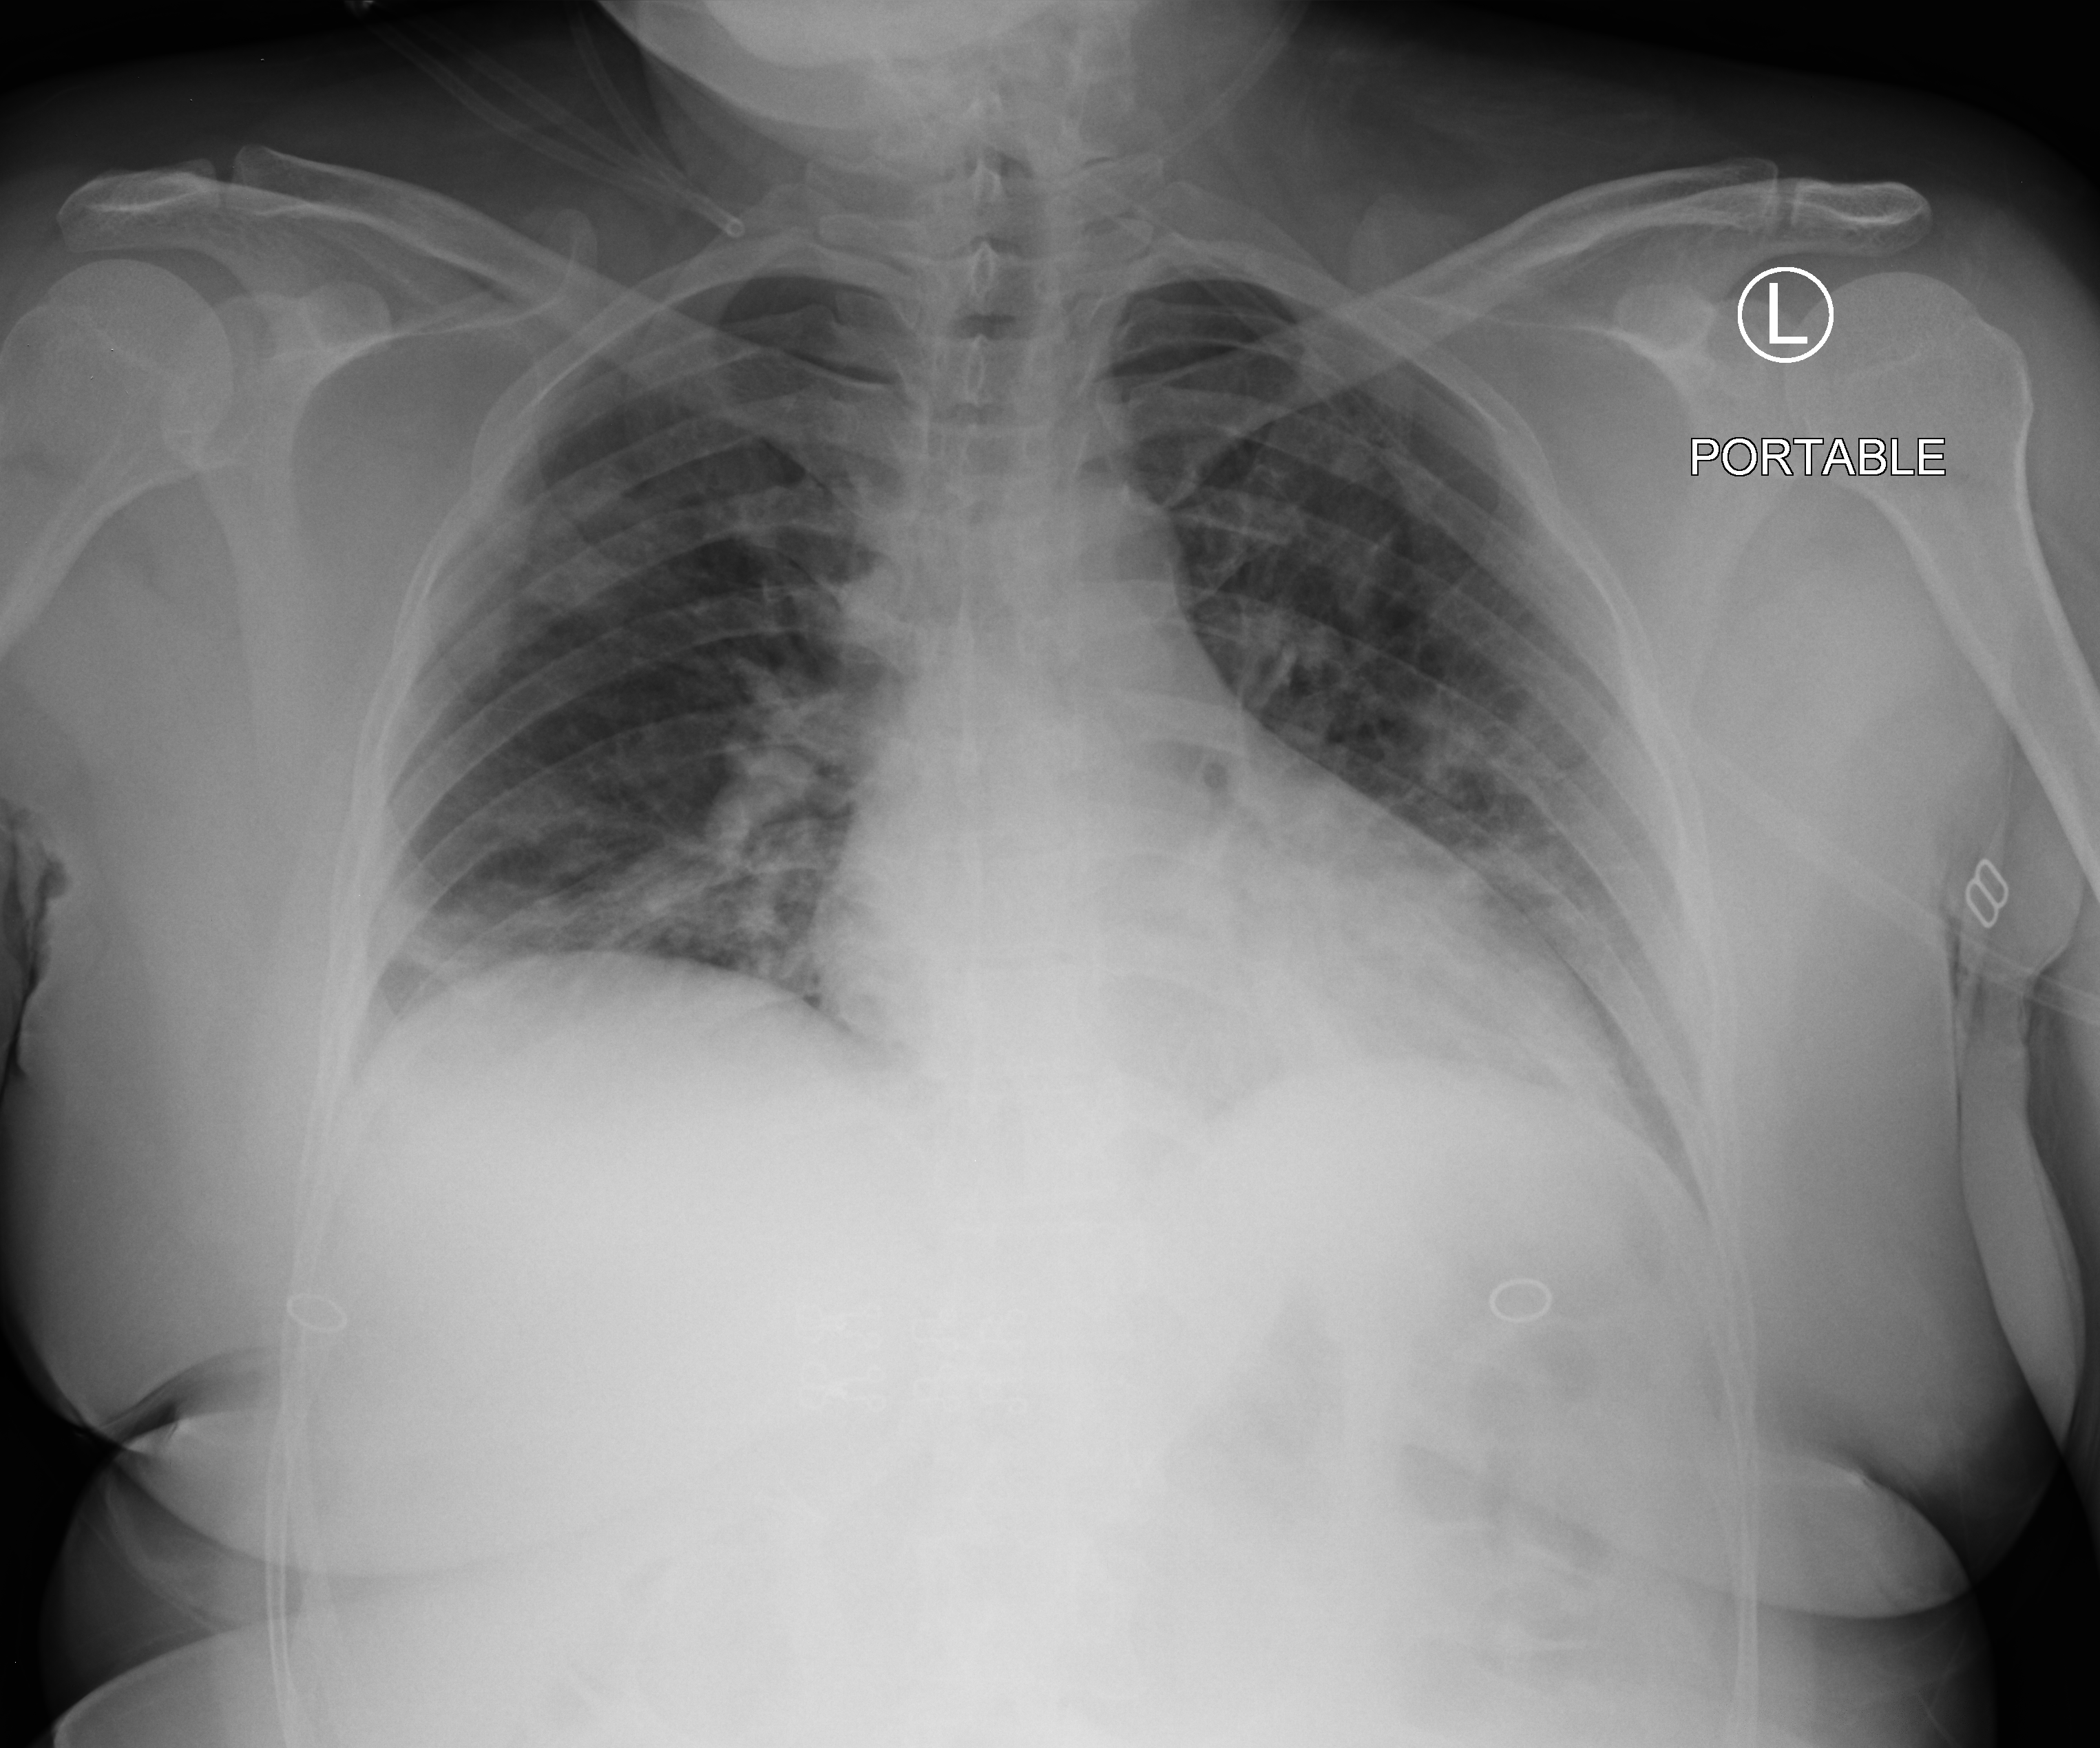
Frontal chest film.
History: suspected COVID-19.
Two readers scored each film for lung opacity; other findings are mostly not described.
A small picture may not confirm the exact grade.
Right lung: one reader saw mixed opacity, mostly ground-glass, involving 51–75%; the other saw mixed opacity, mostly consolidation, involving 25–50%. Left lung: one reader saw mixed opacity, mostly ground-glass, involving 51–75%; the other saw mixed opacity, mostly consolidation, involving 25–50%.